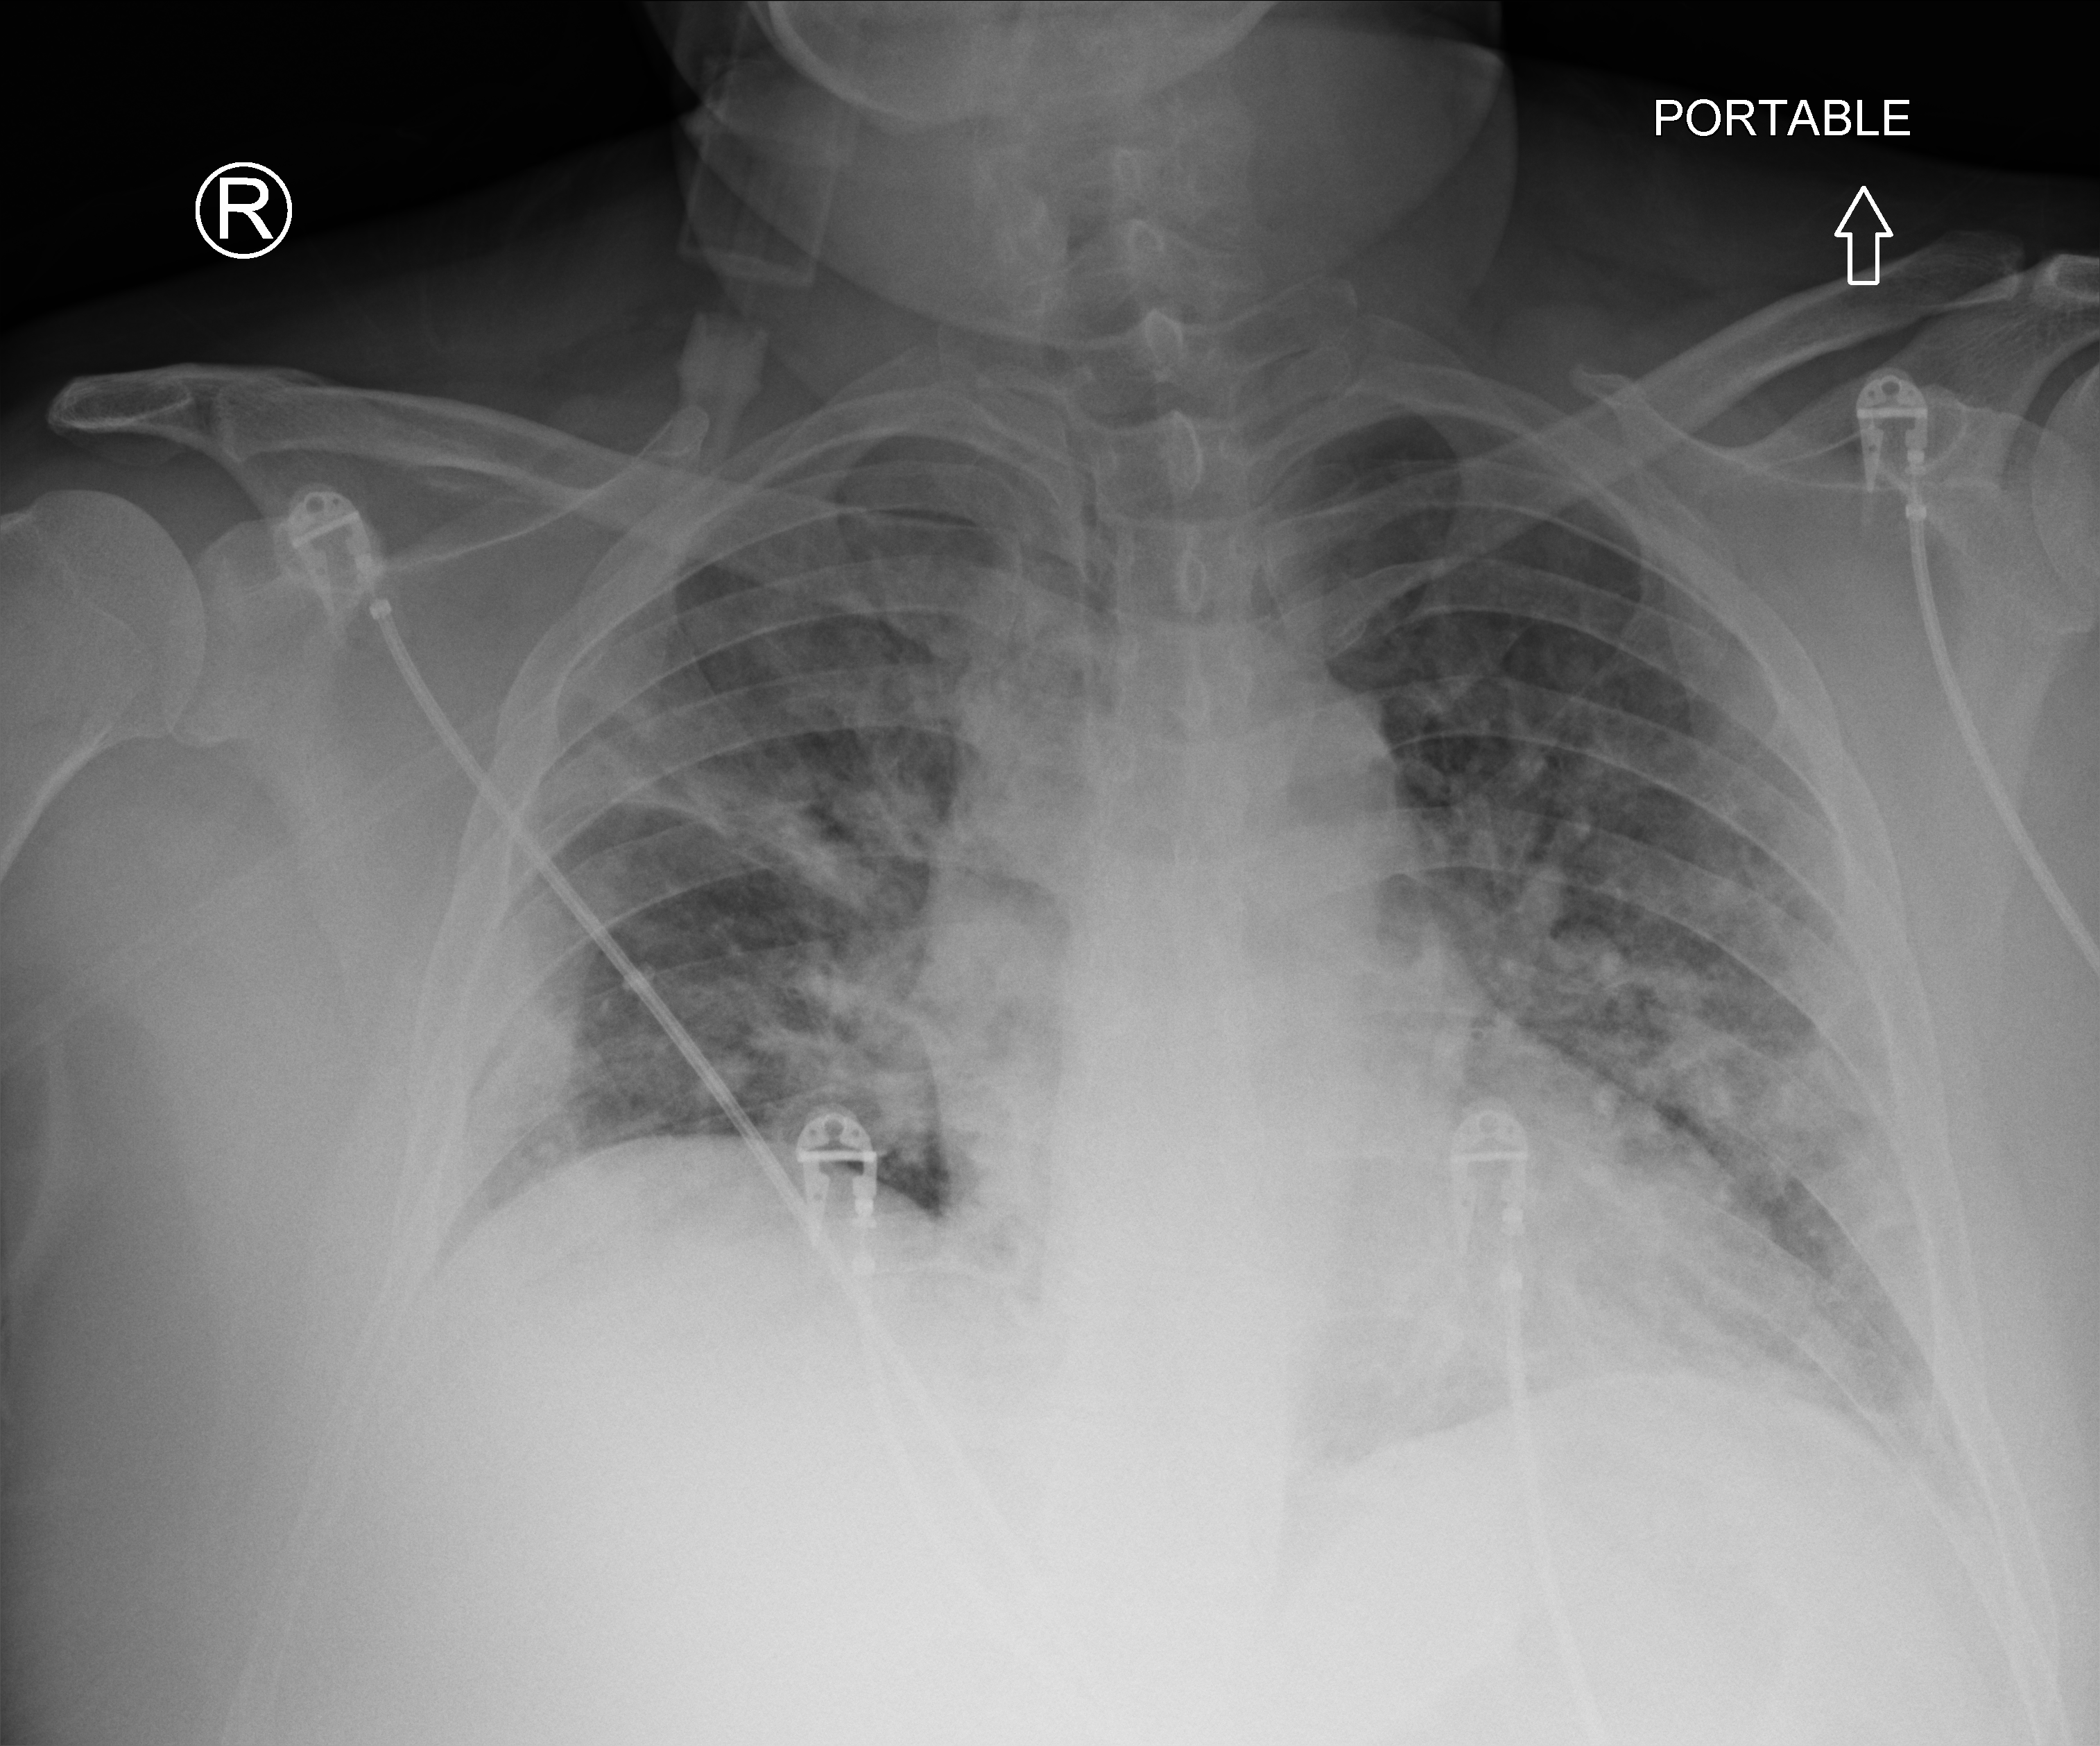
Frontal chest film.
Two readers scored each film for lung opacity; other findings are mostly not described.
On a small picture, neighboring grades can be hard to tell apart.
Right lung: one reader saw mixed opacity, mostly consolidation, involving 51–75%; the other saw mixed opacity, mostly ground-glass, involving over 75%. Left lung: one reader saw mixed opacity, mostly consolidation, involving 51–75%; the other saw mixed opacity, mostly ground-glass, involving over 75%.